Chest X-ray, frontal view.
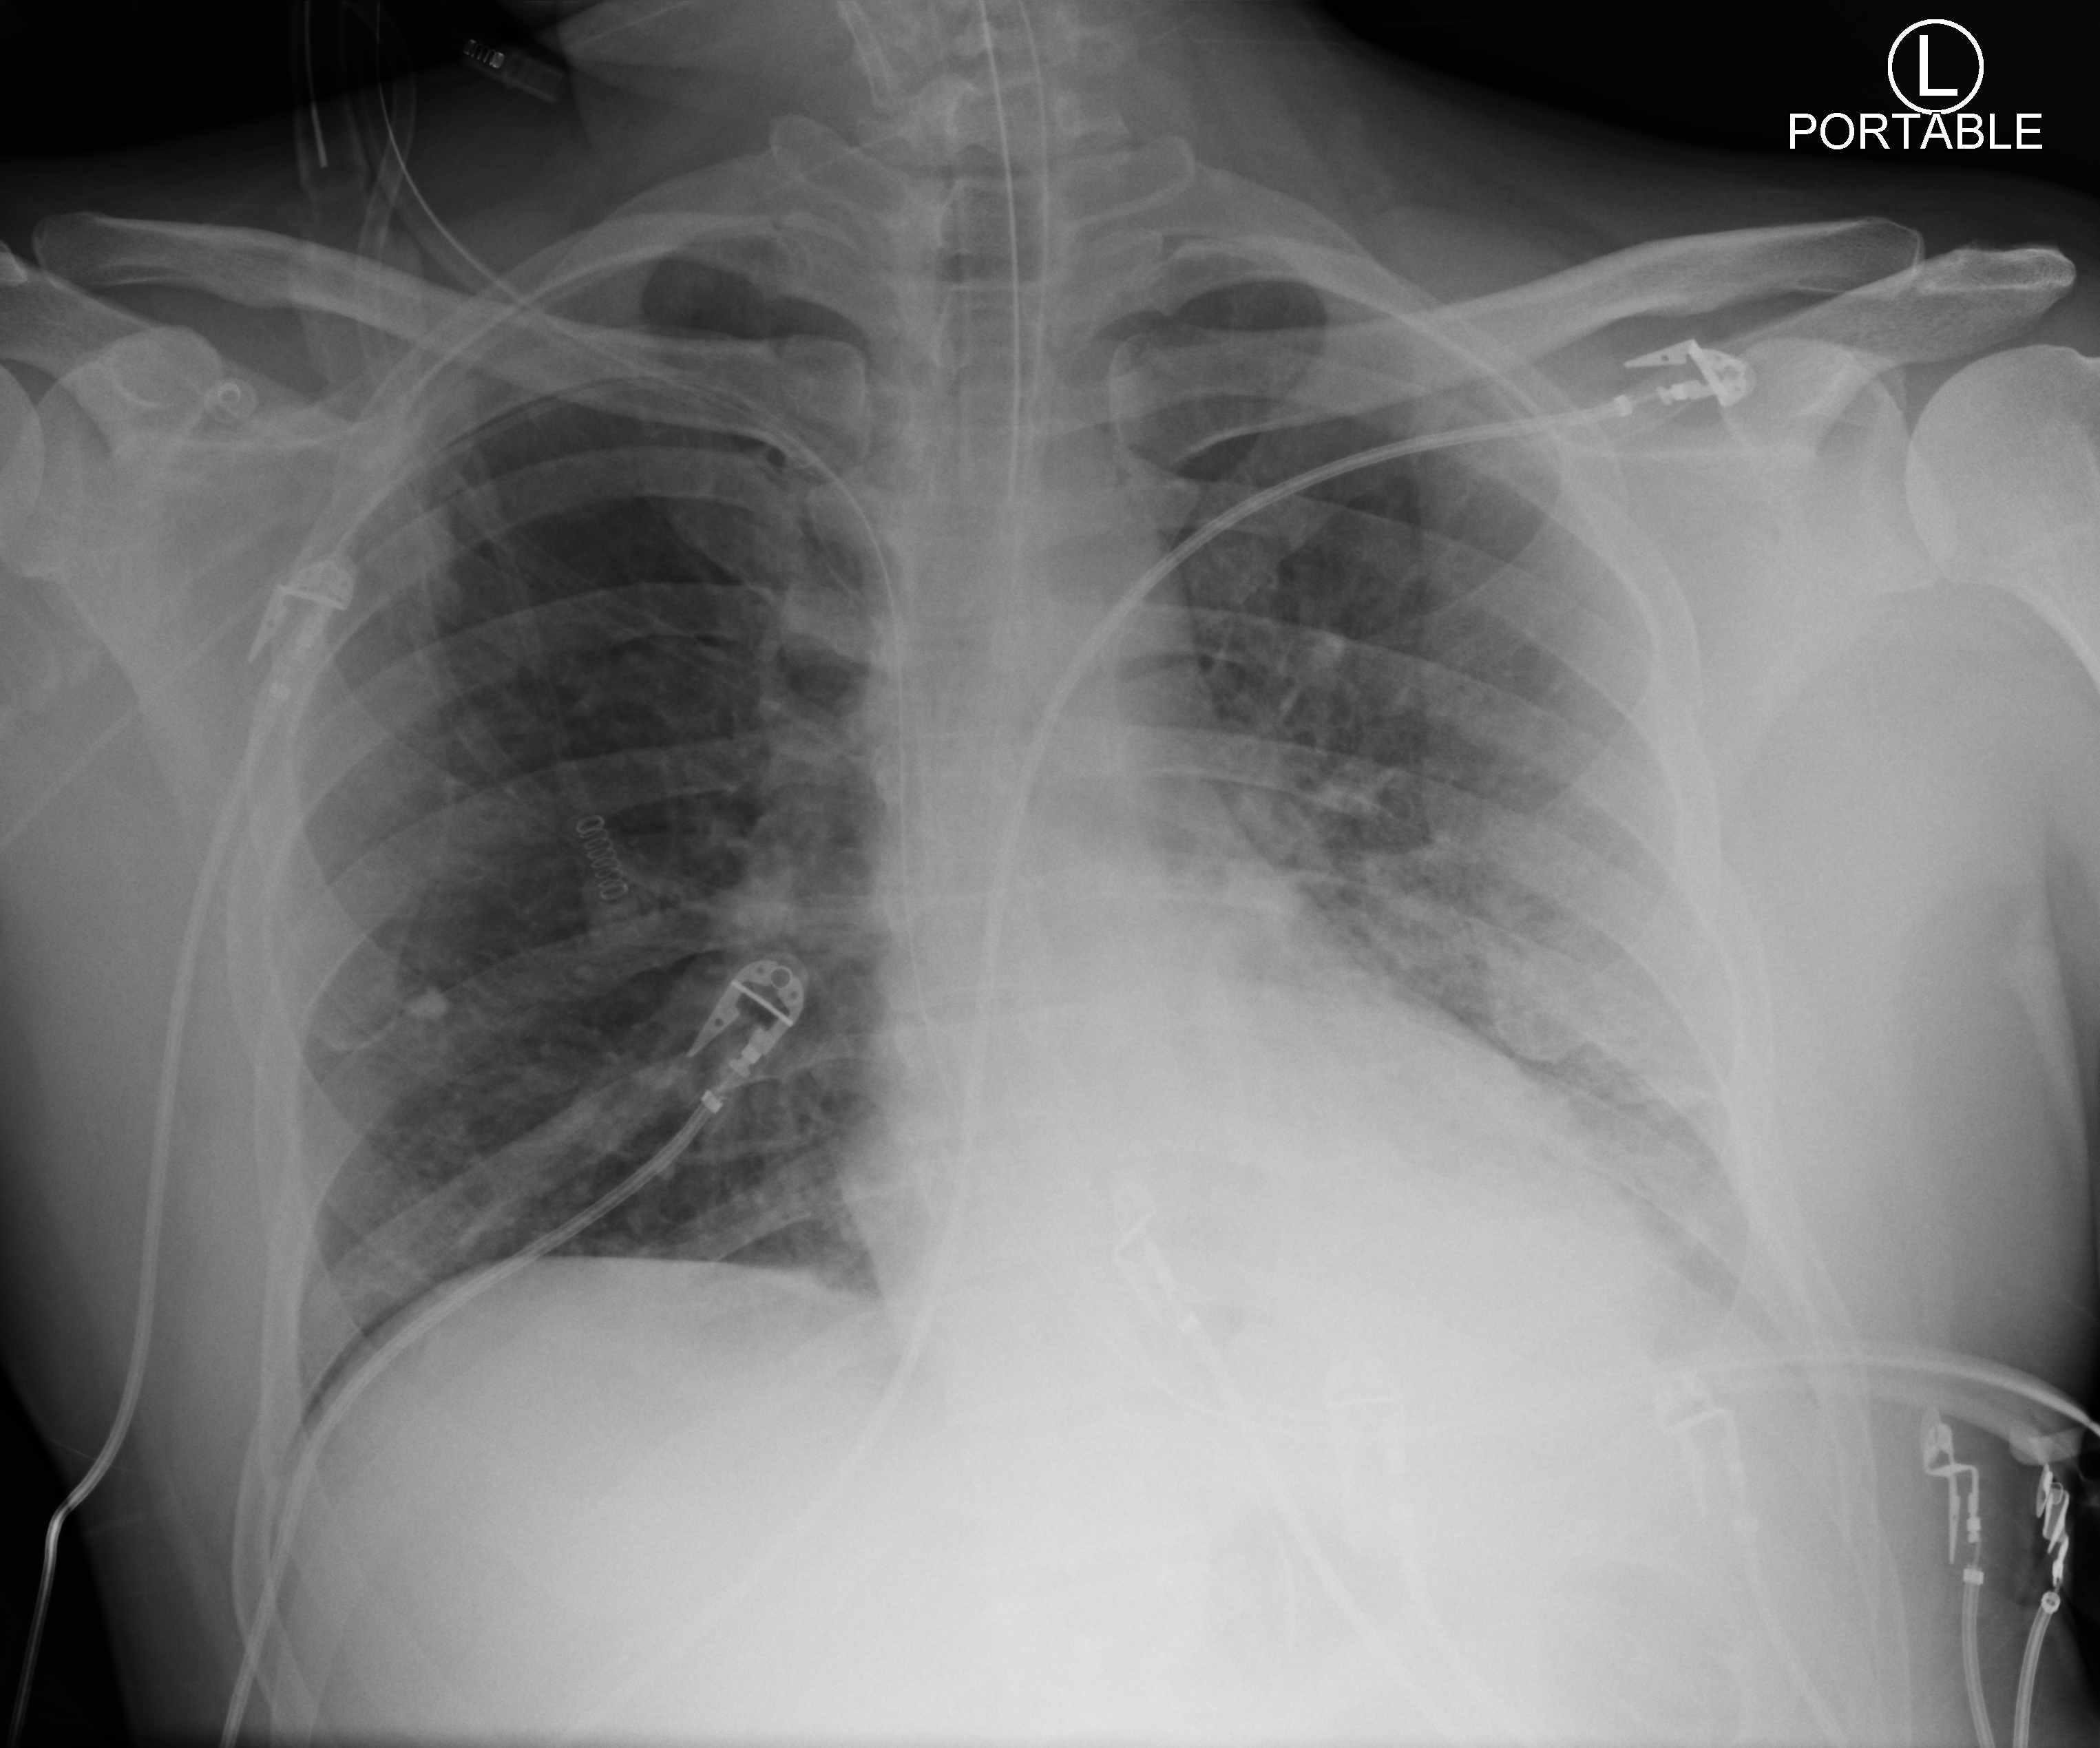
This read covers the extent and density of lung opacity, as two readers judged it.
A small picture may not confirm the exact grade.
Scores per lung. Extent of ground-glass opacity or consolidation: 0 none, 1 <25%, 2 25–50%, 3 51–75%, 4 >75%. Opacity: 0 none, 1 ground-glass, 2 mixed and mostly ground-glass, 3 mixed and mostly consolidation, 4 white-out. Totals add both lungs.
Reader 1: extent right 1, left 2 (total 3); opacity right 1, left 1 (total 2).
Reader 2: extent right 1, left 2 (total 3); opacity right 2, left 2 (total 4).